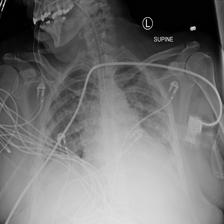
Chest X-ray, frontal view.
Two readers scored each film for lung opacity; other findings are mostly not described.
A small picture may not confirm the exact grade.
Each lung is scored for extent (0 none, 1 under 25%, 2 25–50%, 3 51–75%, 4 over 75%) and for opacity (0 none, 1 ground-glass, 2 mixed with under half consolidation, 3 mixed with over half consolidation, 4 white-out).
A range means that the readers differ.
Right lung extent 3–4, opacity 2–3; left lung extent 3–4, opacity 3. Mean totals: extent 7 of 8, opacity 5.5 of 8.